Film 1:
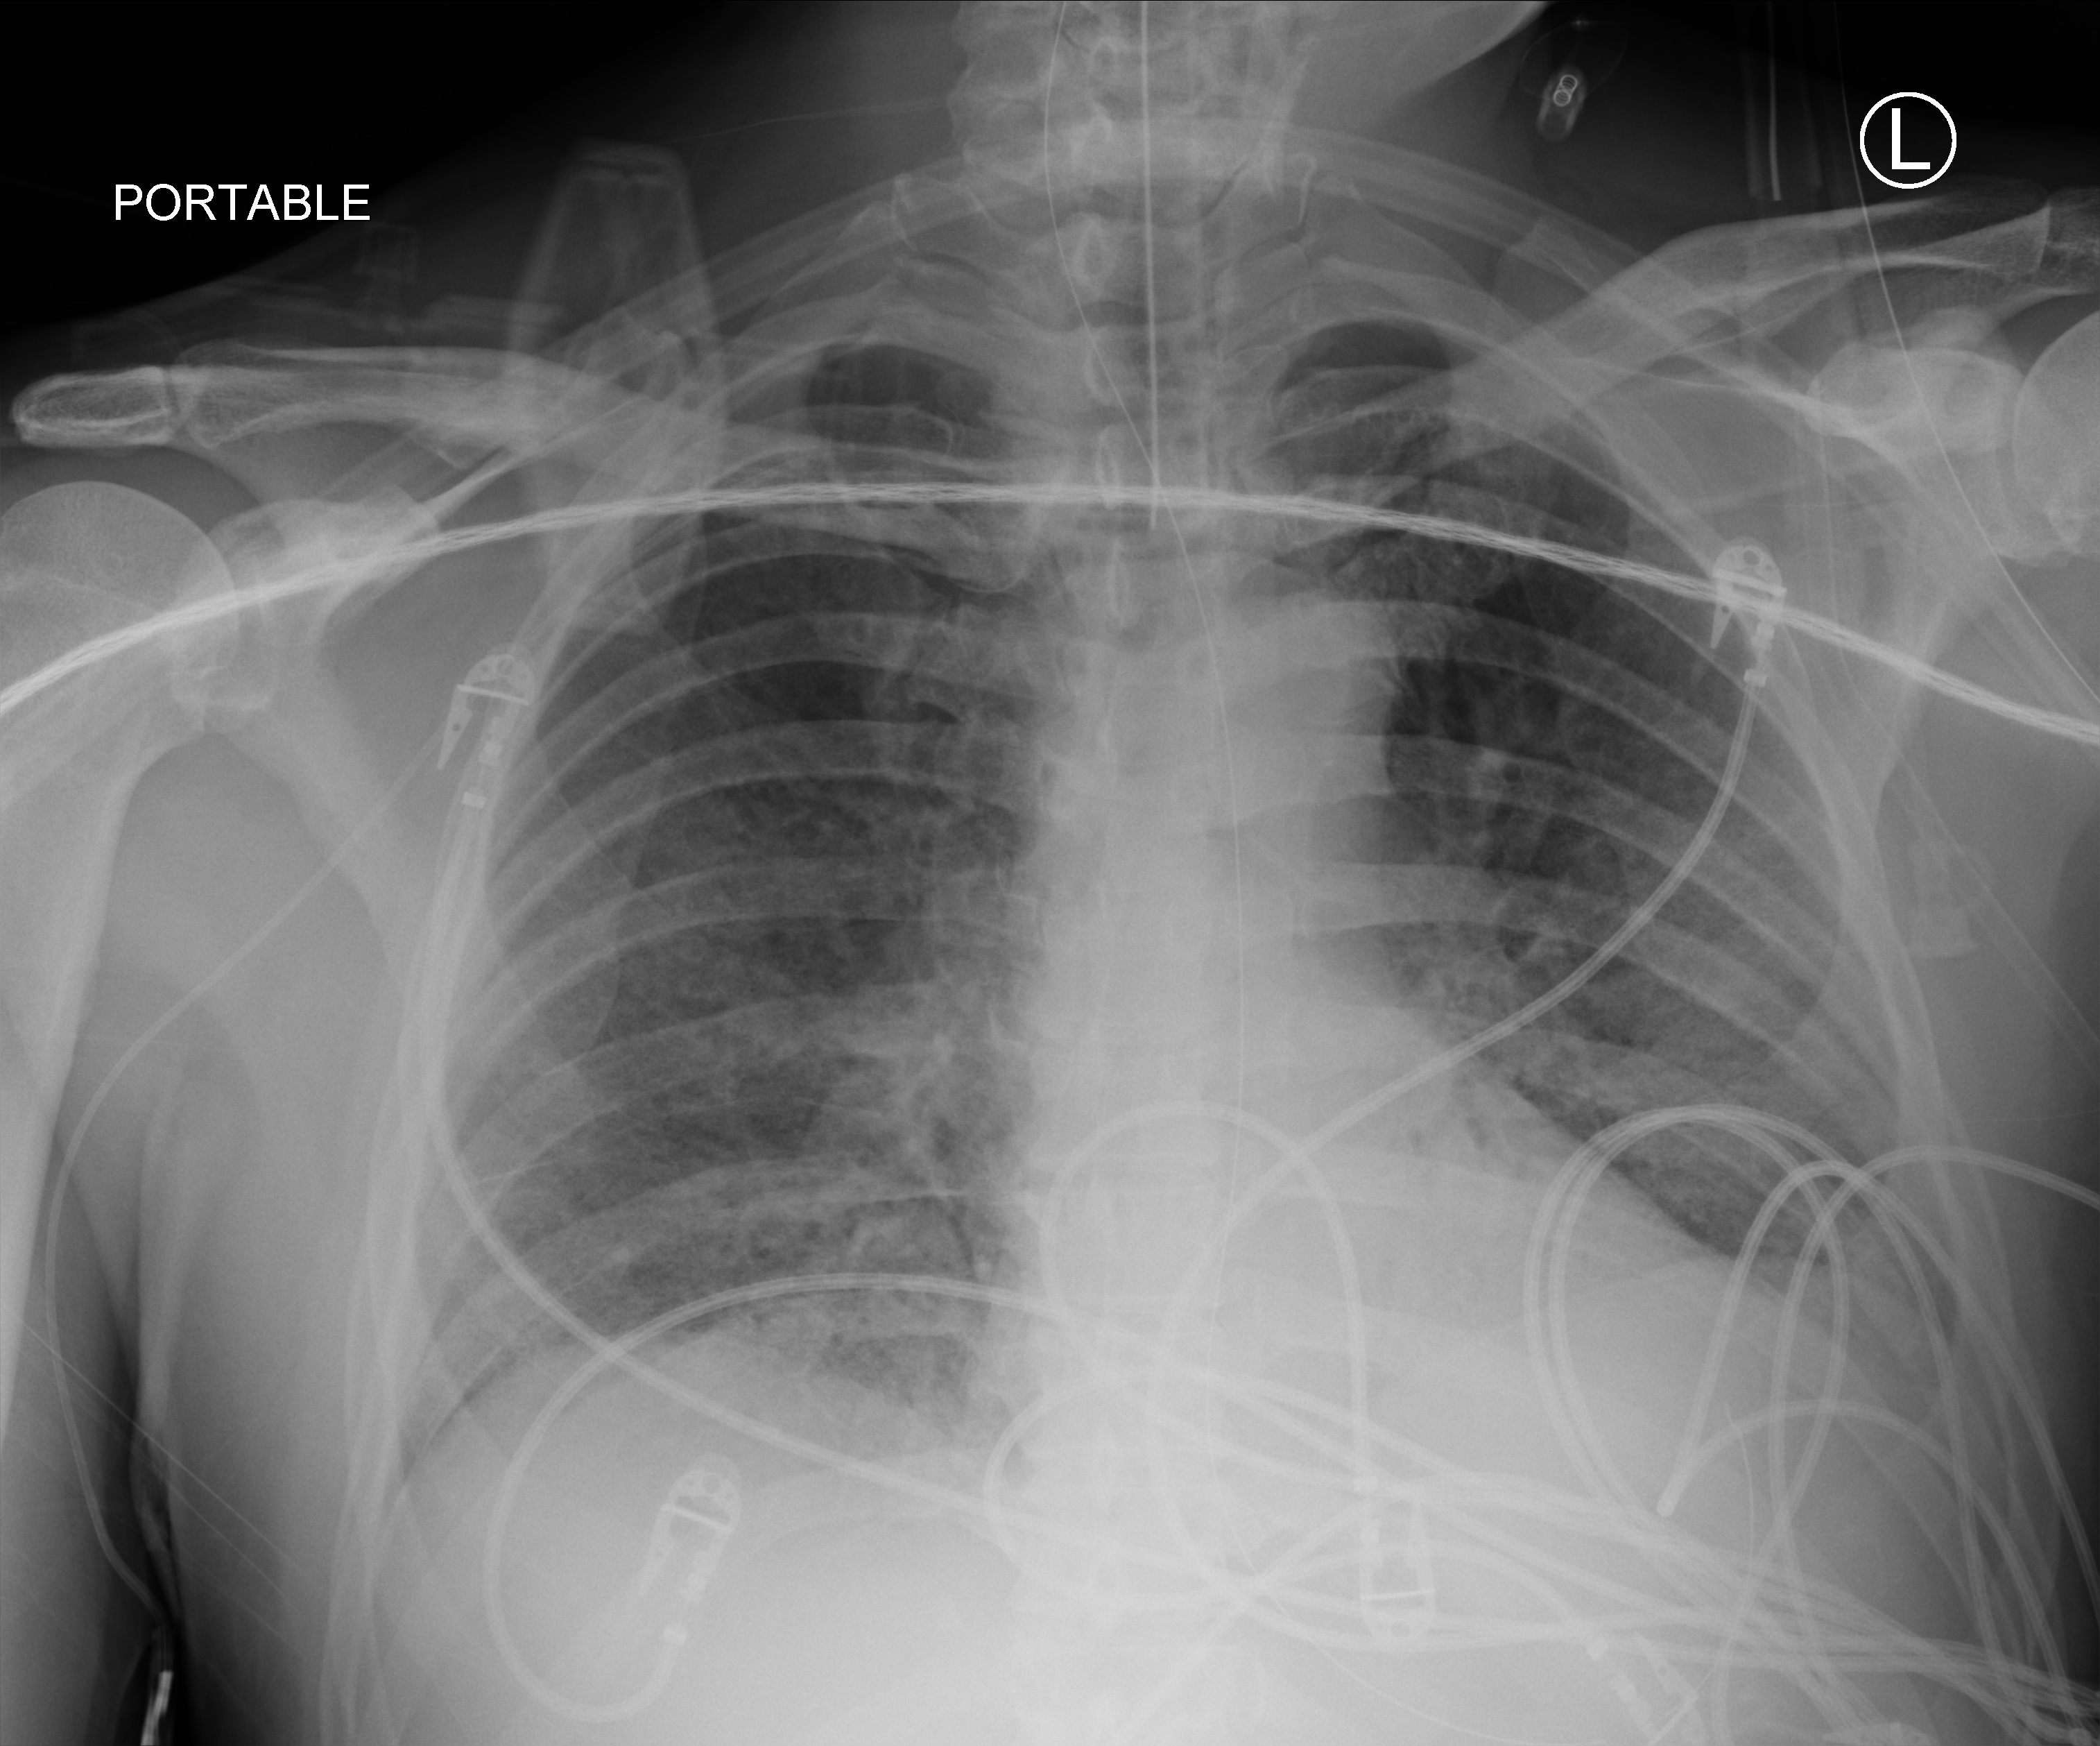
Frontal chest film.
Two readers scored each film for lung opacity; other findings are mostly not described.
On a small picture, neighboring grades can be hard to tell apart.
Right lung: ground-glass opacity, involving up to 50% (readers differ). Left lung: ground-glass opacity, involving 25–50%.
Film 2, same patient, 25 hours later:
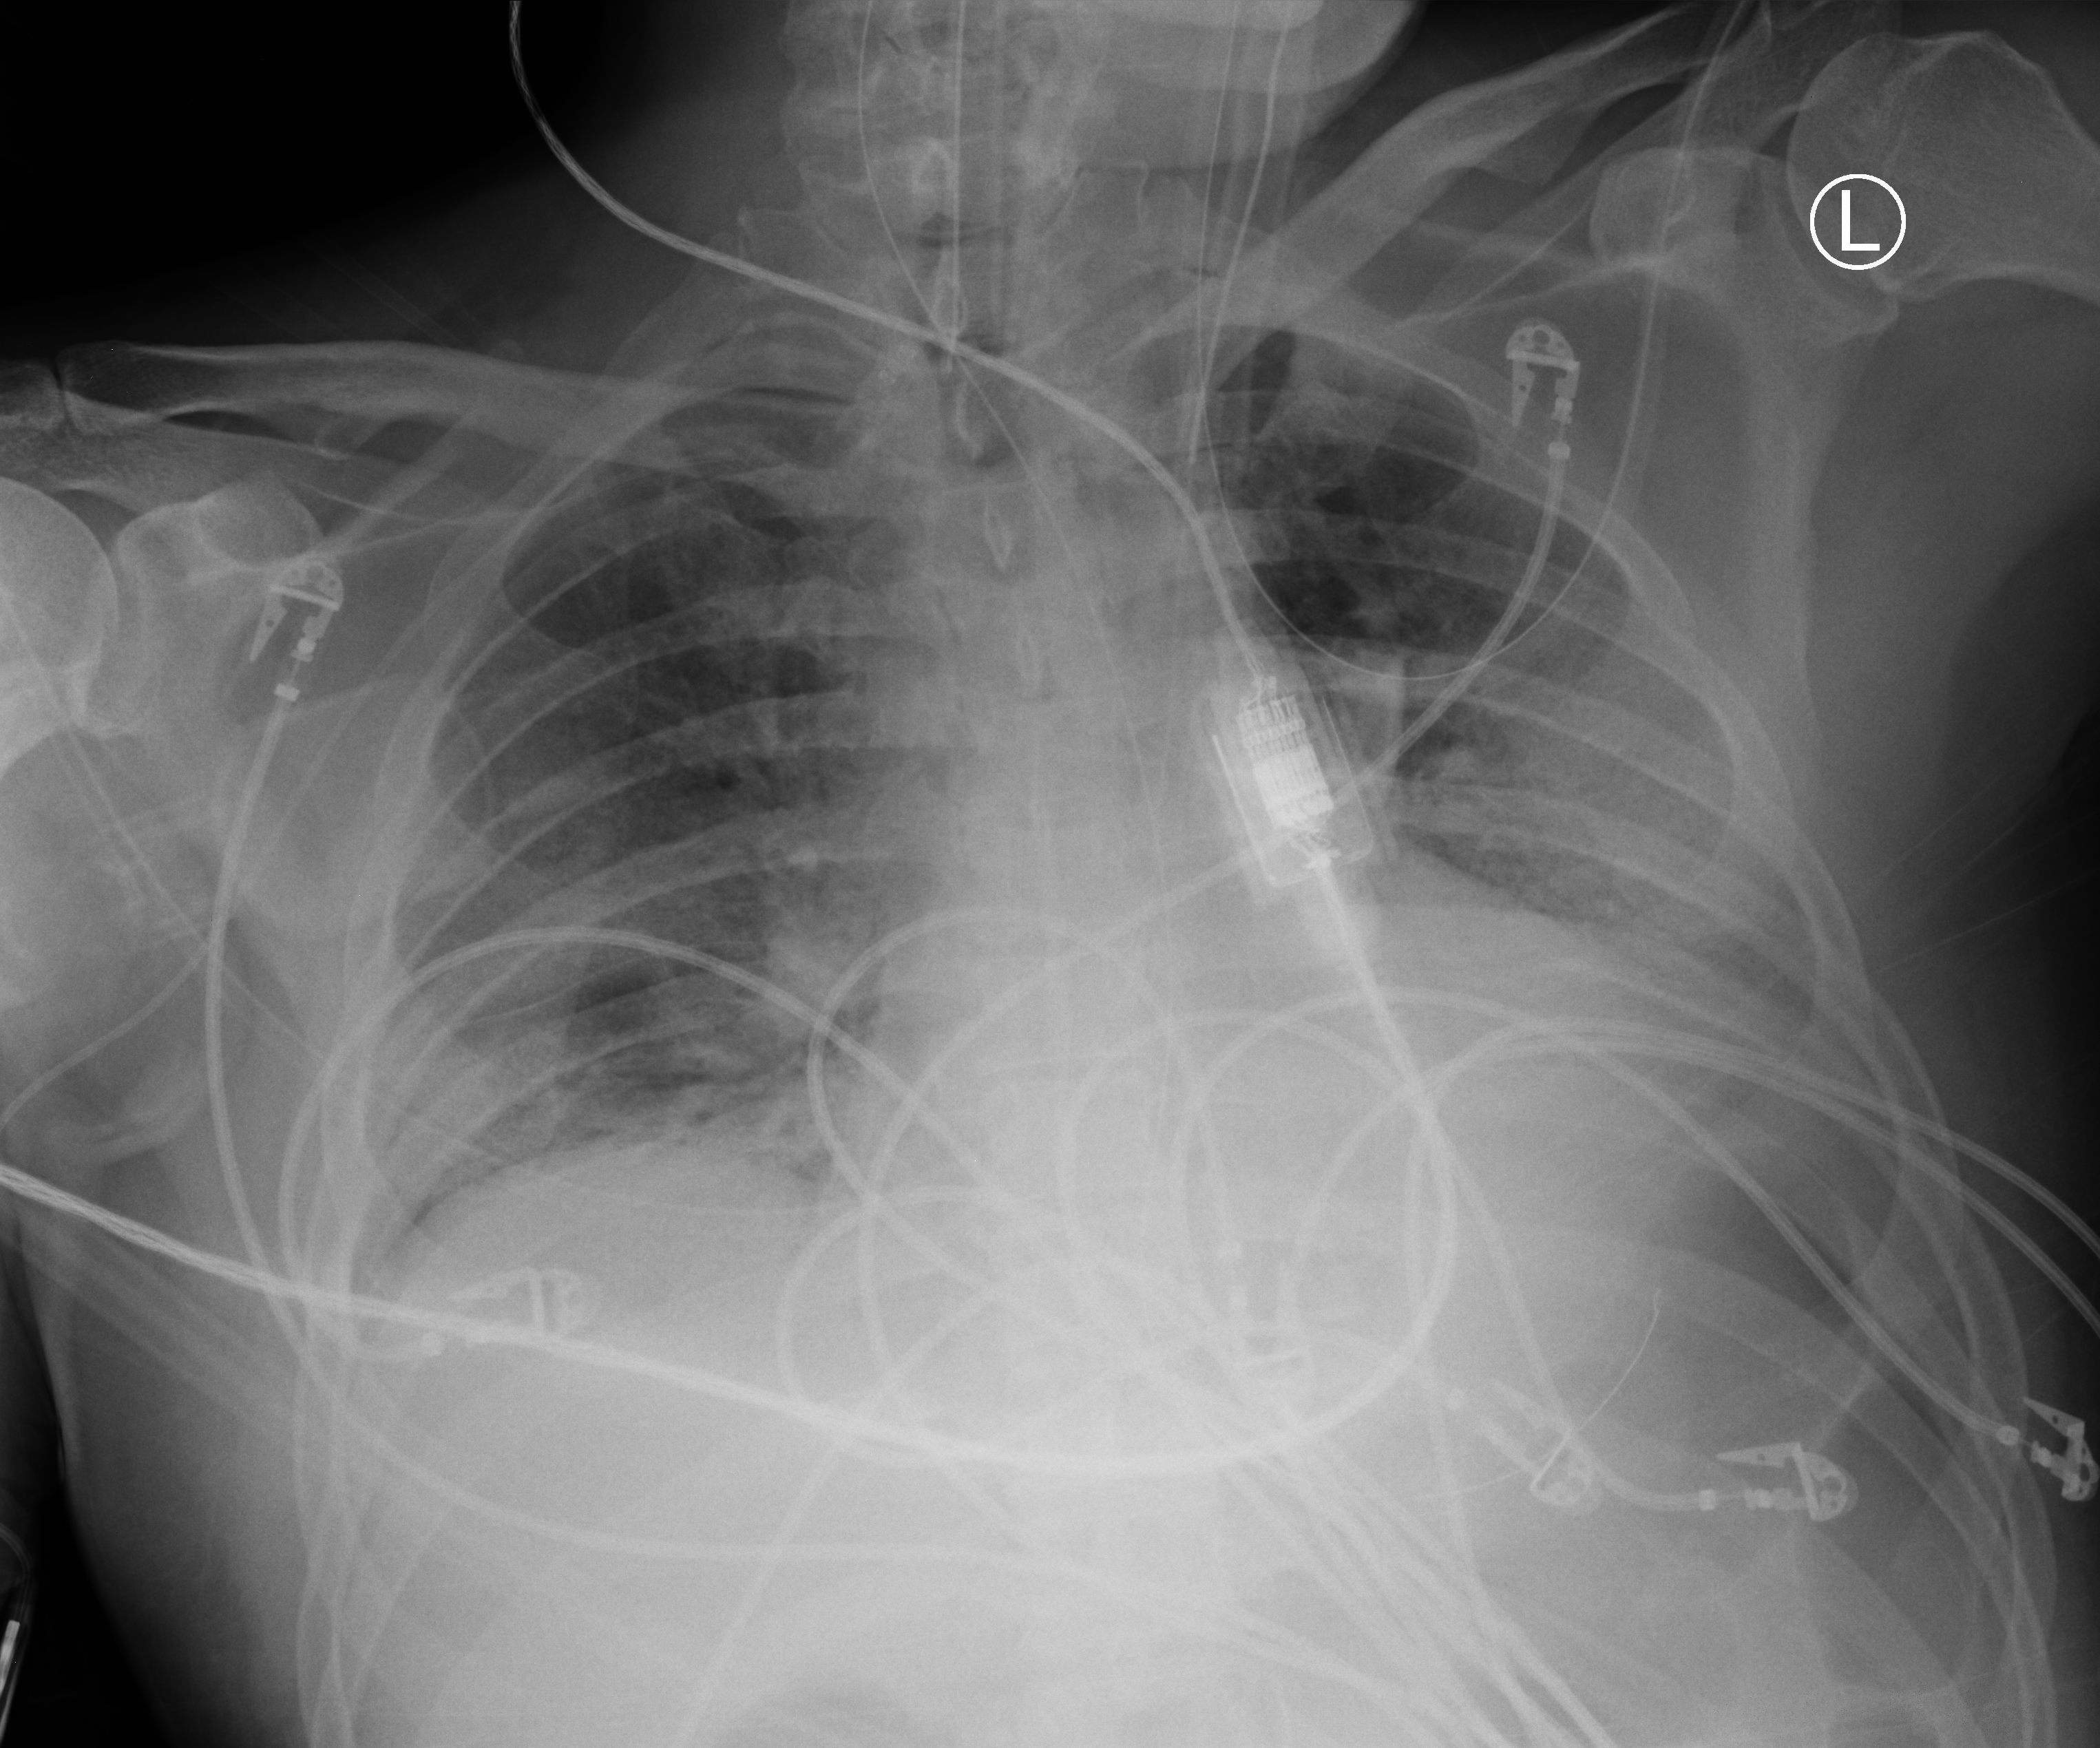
Right lung: ground-glass opacity, involving 25–50%. Left lung: one reader saw ground-glass opacity, involving 25–50%; the other saw mixed opacity, mostly ground-glass, involving 25–50%.
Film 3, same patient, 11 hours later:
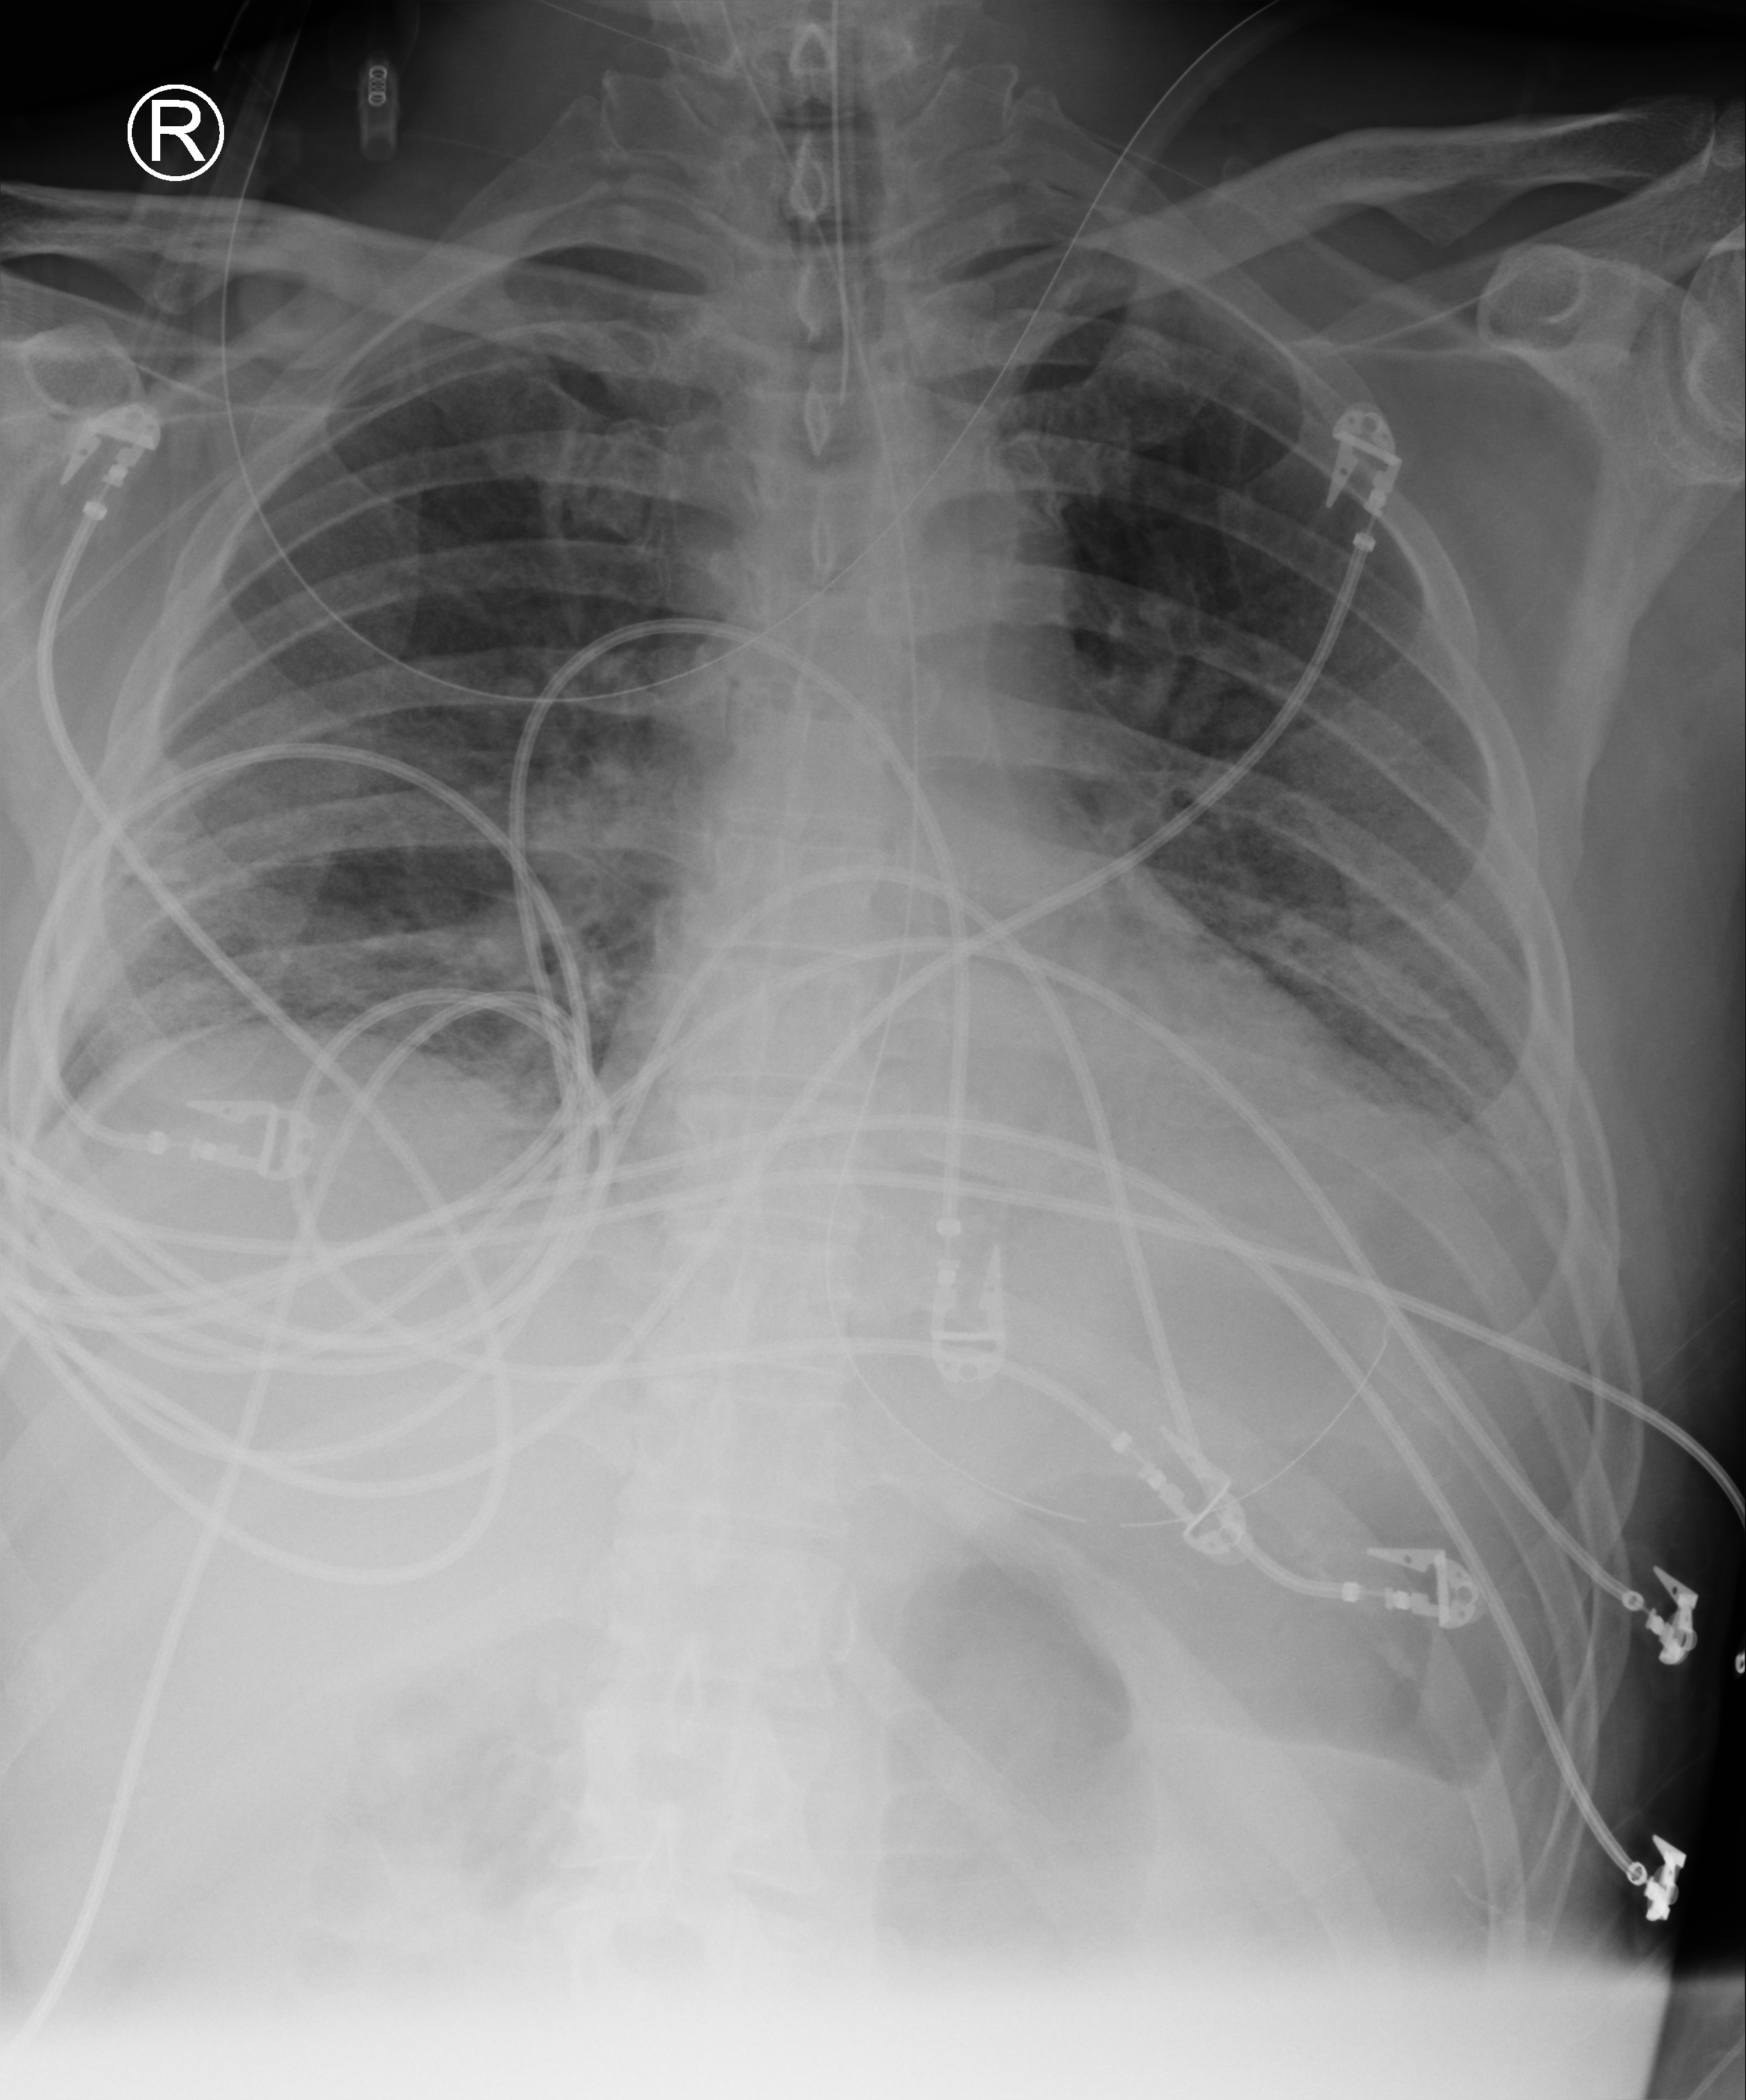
Right lung: ground-glass opacity, involving up to 50% (readers differ). Left lung: ground-glass opacity, involving up to 50% (readers differ).
Mean total extent fell from 3.5 of 8 on the first film to 3 on the last.